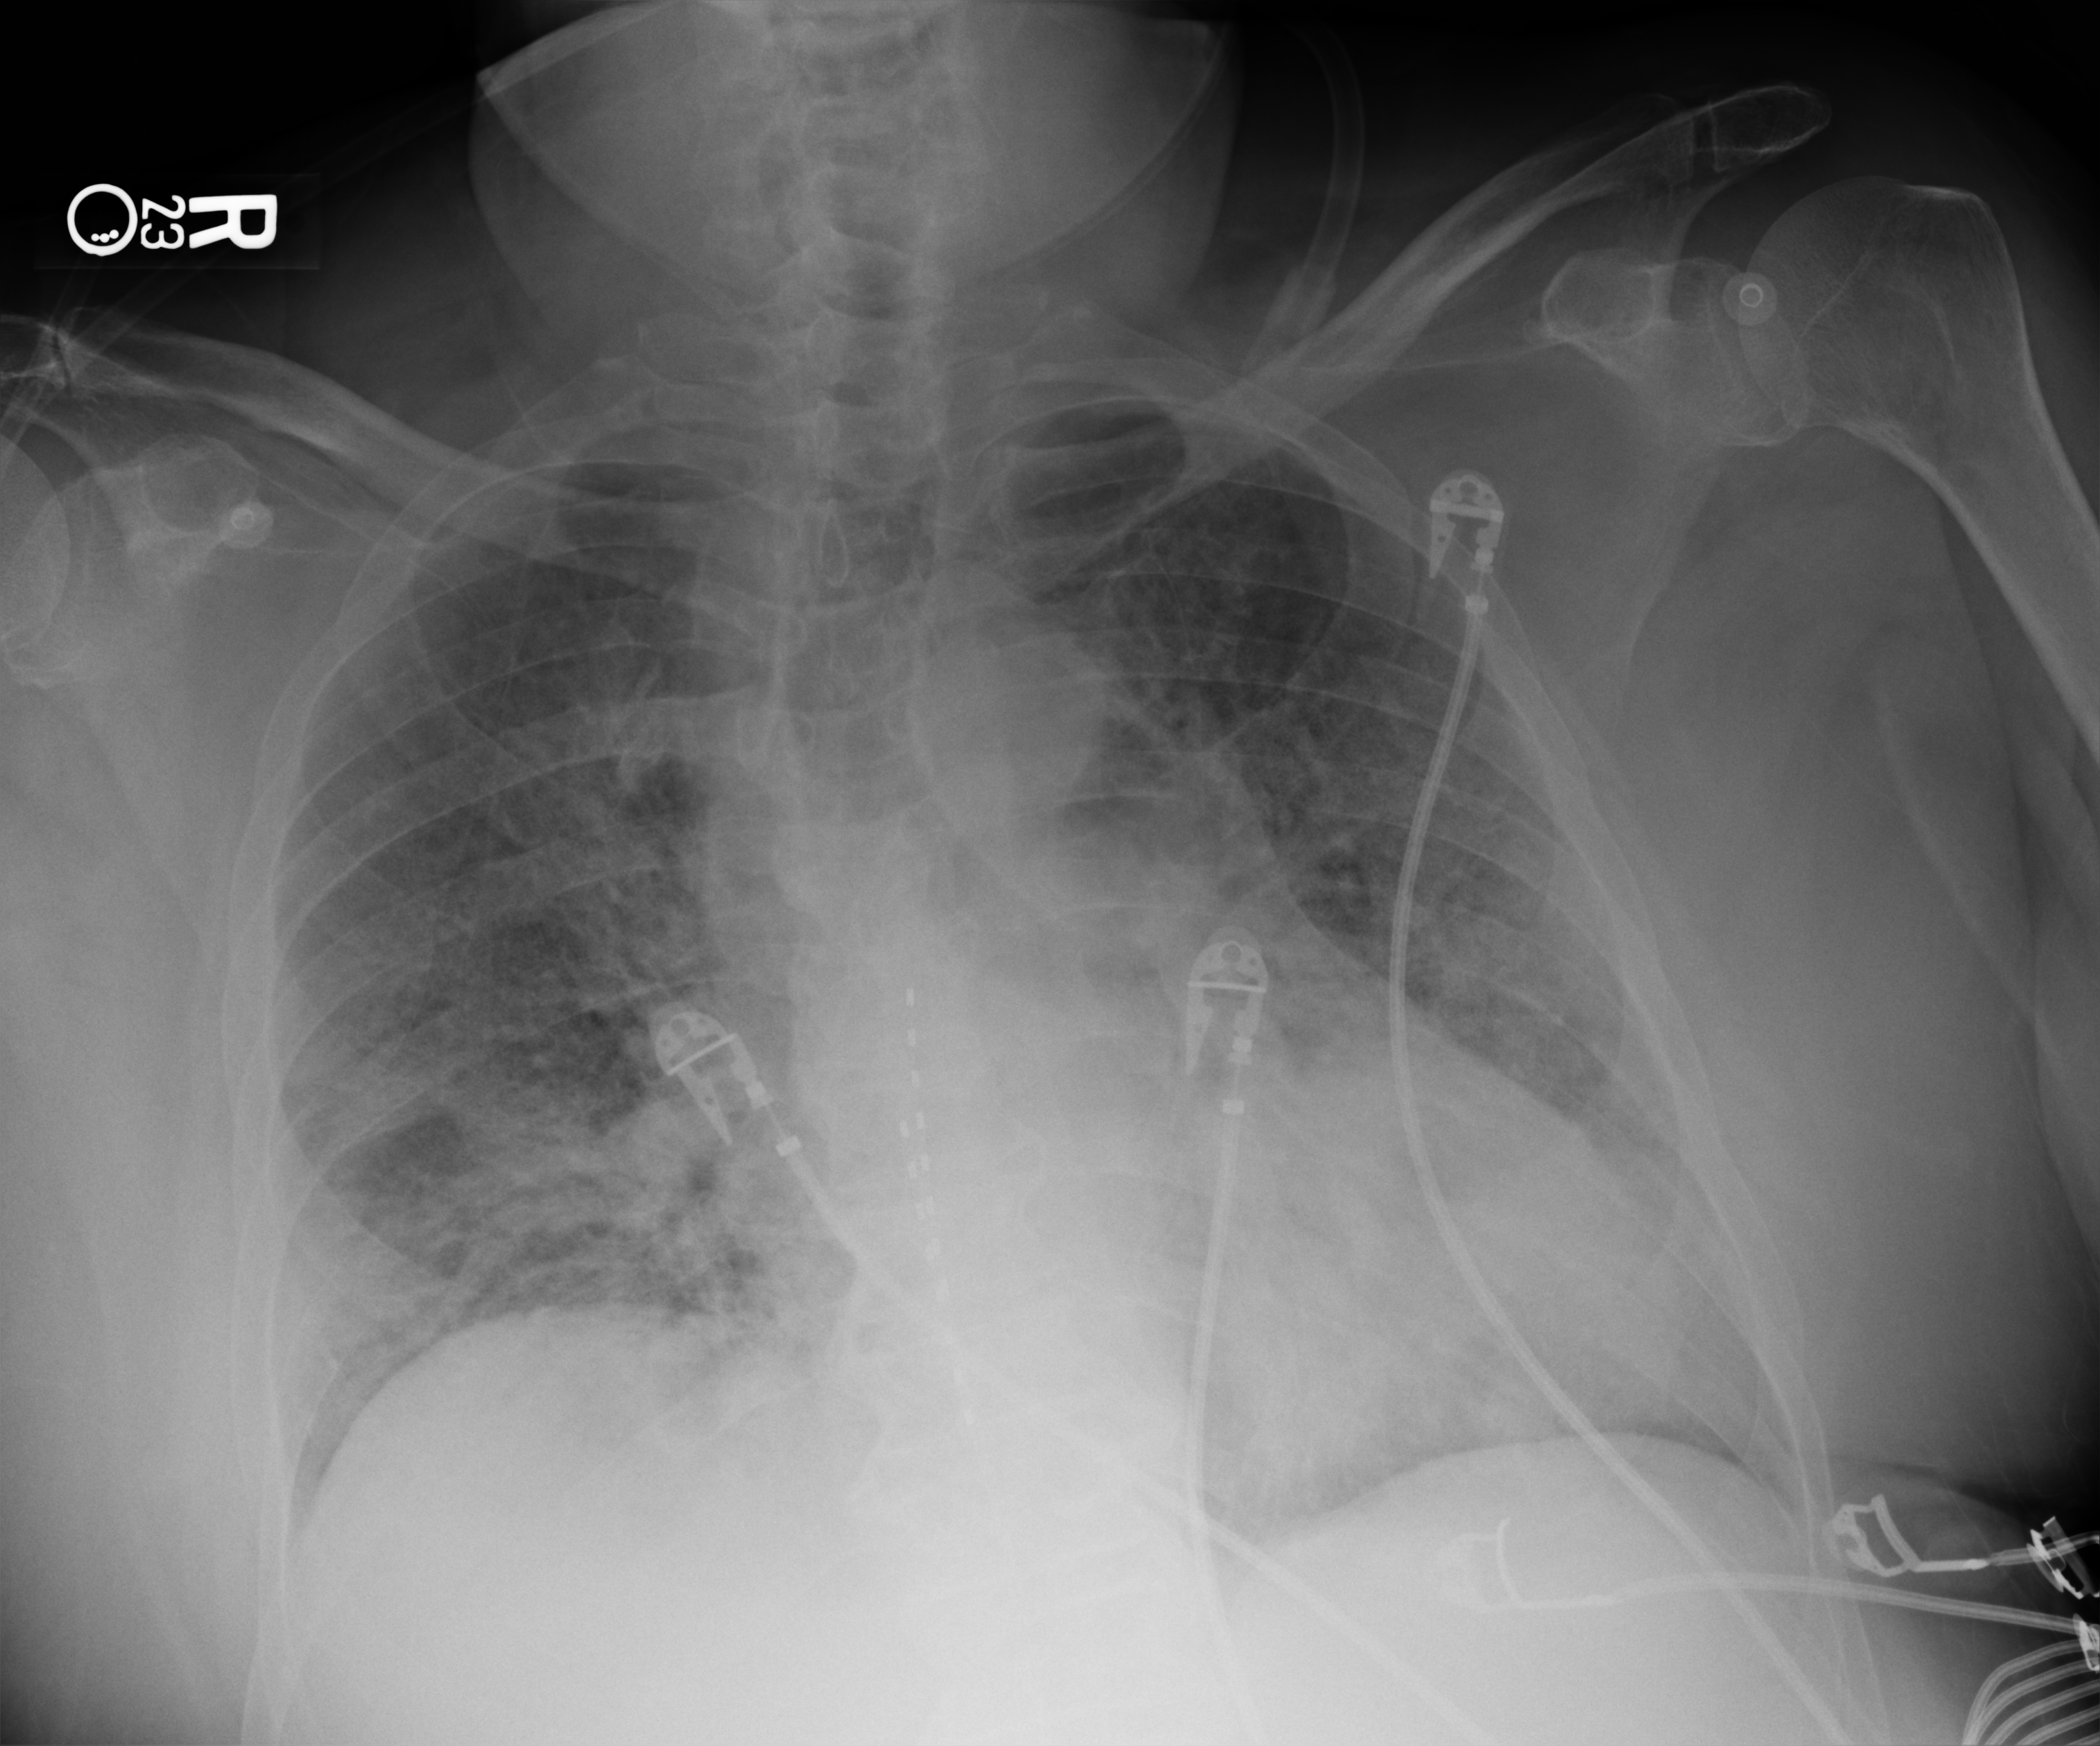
Frontal chest film.
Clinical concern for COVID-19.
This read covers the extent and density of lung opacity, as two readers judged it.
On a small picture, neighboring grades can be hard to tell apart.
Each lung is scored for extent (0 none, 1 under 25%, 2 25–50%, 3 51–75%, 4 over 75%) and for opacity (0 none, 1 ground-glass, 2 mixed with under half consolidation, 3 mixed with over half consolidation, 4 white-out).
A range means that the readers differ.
Right lung extent 2–3, opacity 2; left lung extent 3, opacity 2. Mean totals: extent 5.5 of 8, opacity 4 of 8.